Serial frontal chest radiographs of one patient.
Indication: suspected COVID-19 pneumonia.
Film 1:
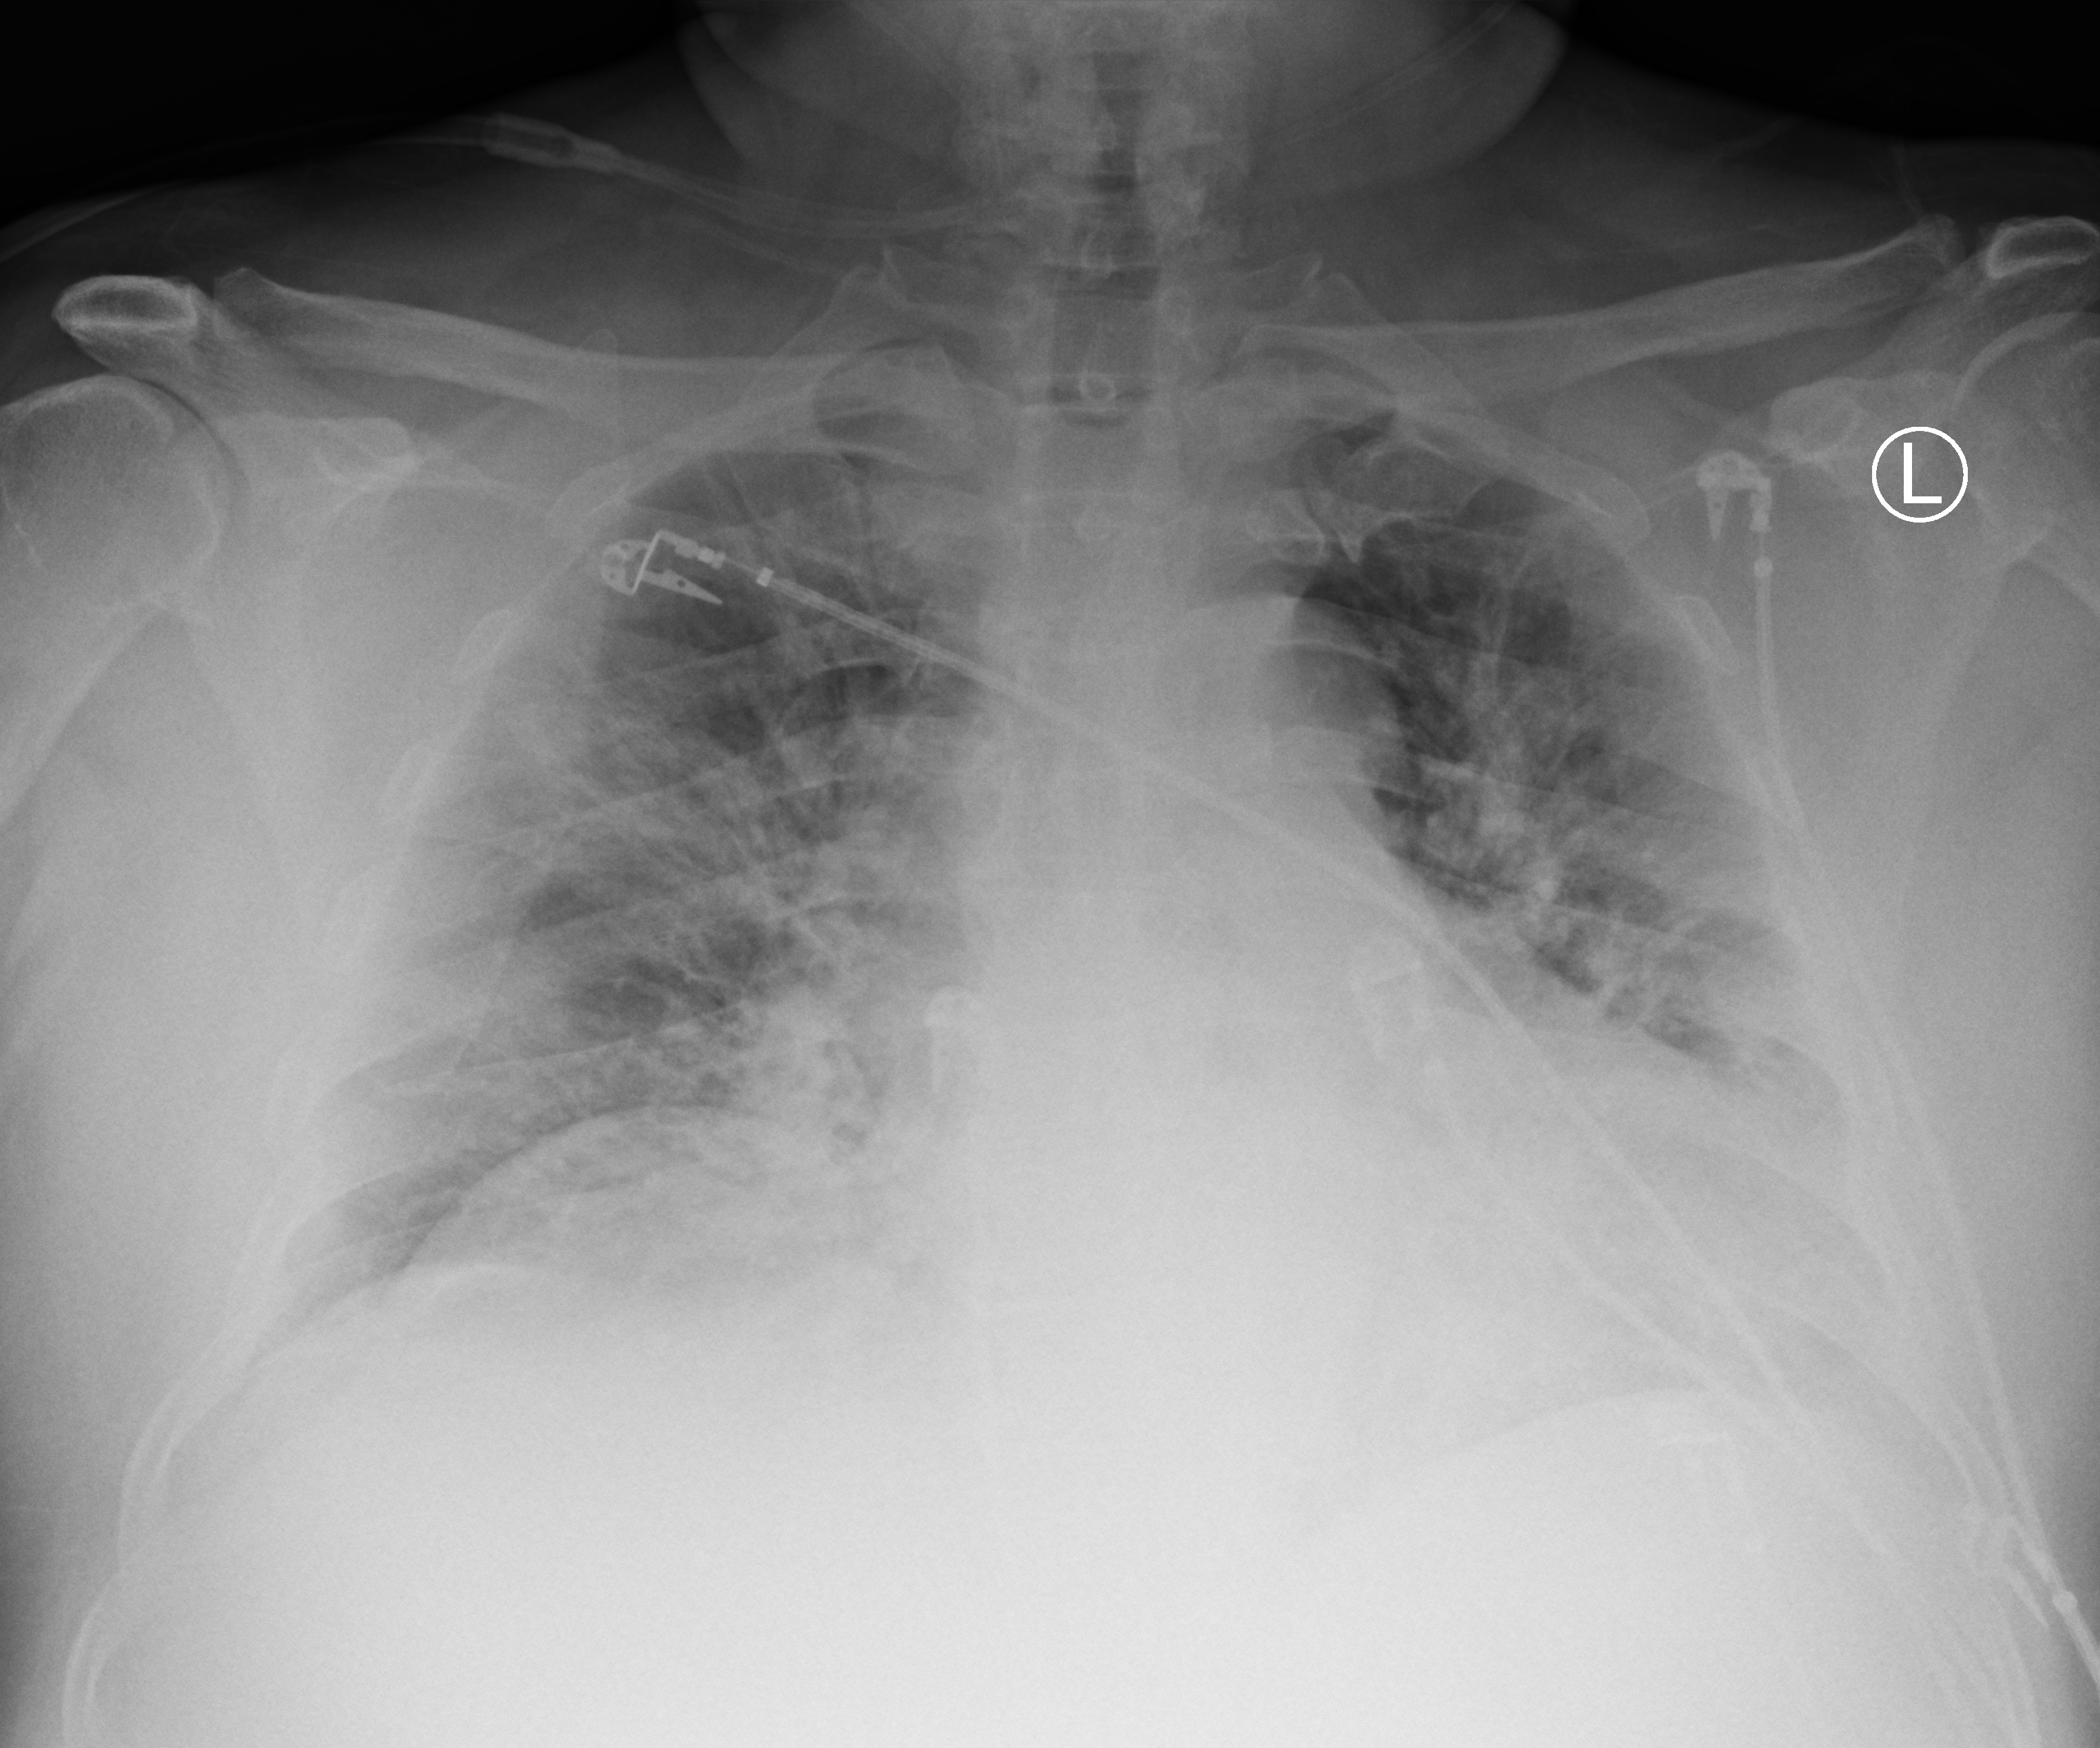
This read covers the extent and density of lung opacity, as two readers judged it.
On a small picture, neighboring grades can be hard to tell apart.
Right lung: one reader saw mixed opacity, mostly ground-glass, involving 51–75%; the other saw ground-glass opacity, involving 51–75%. Left lung: mixed opacity, mostly ground-glass, involving 25–75% (readers differ).
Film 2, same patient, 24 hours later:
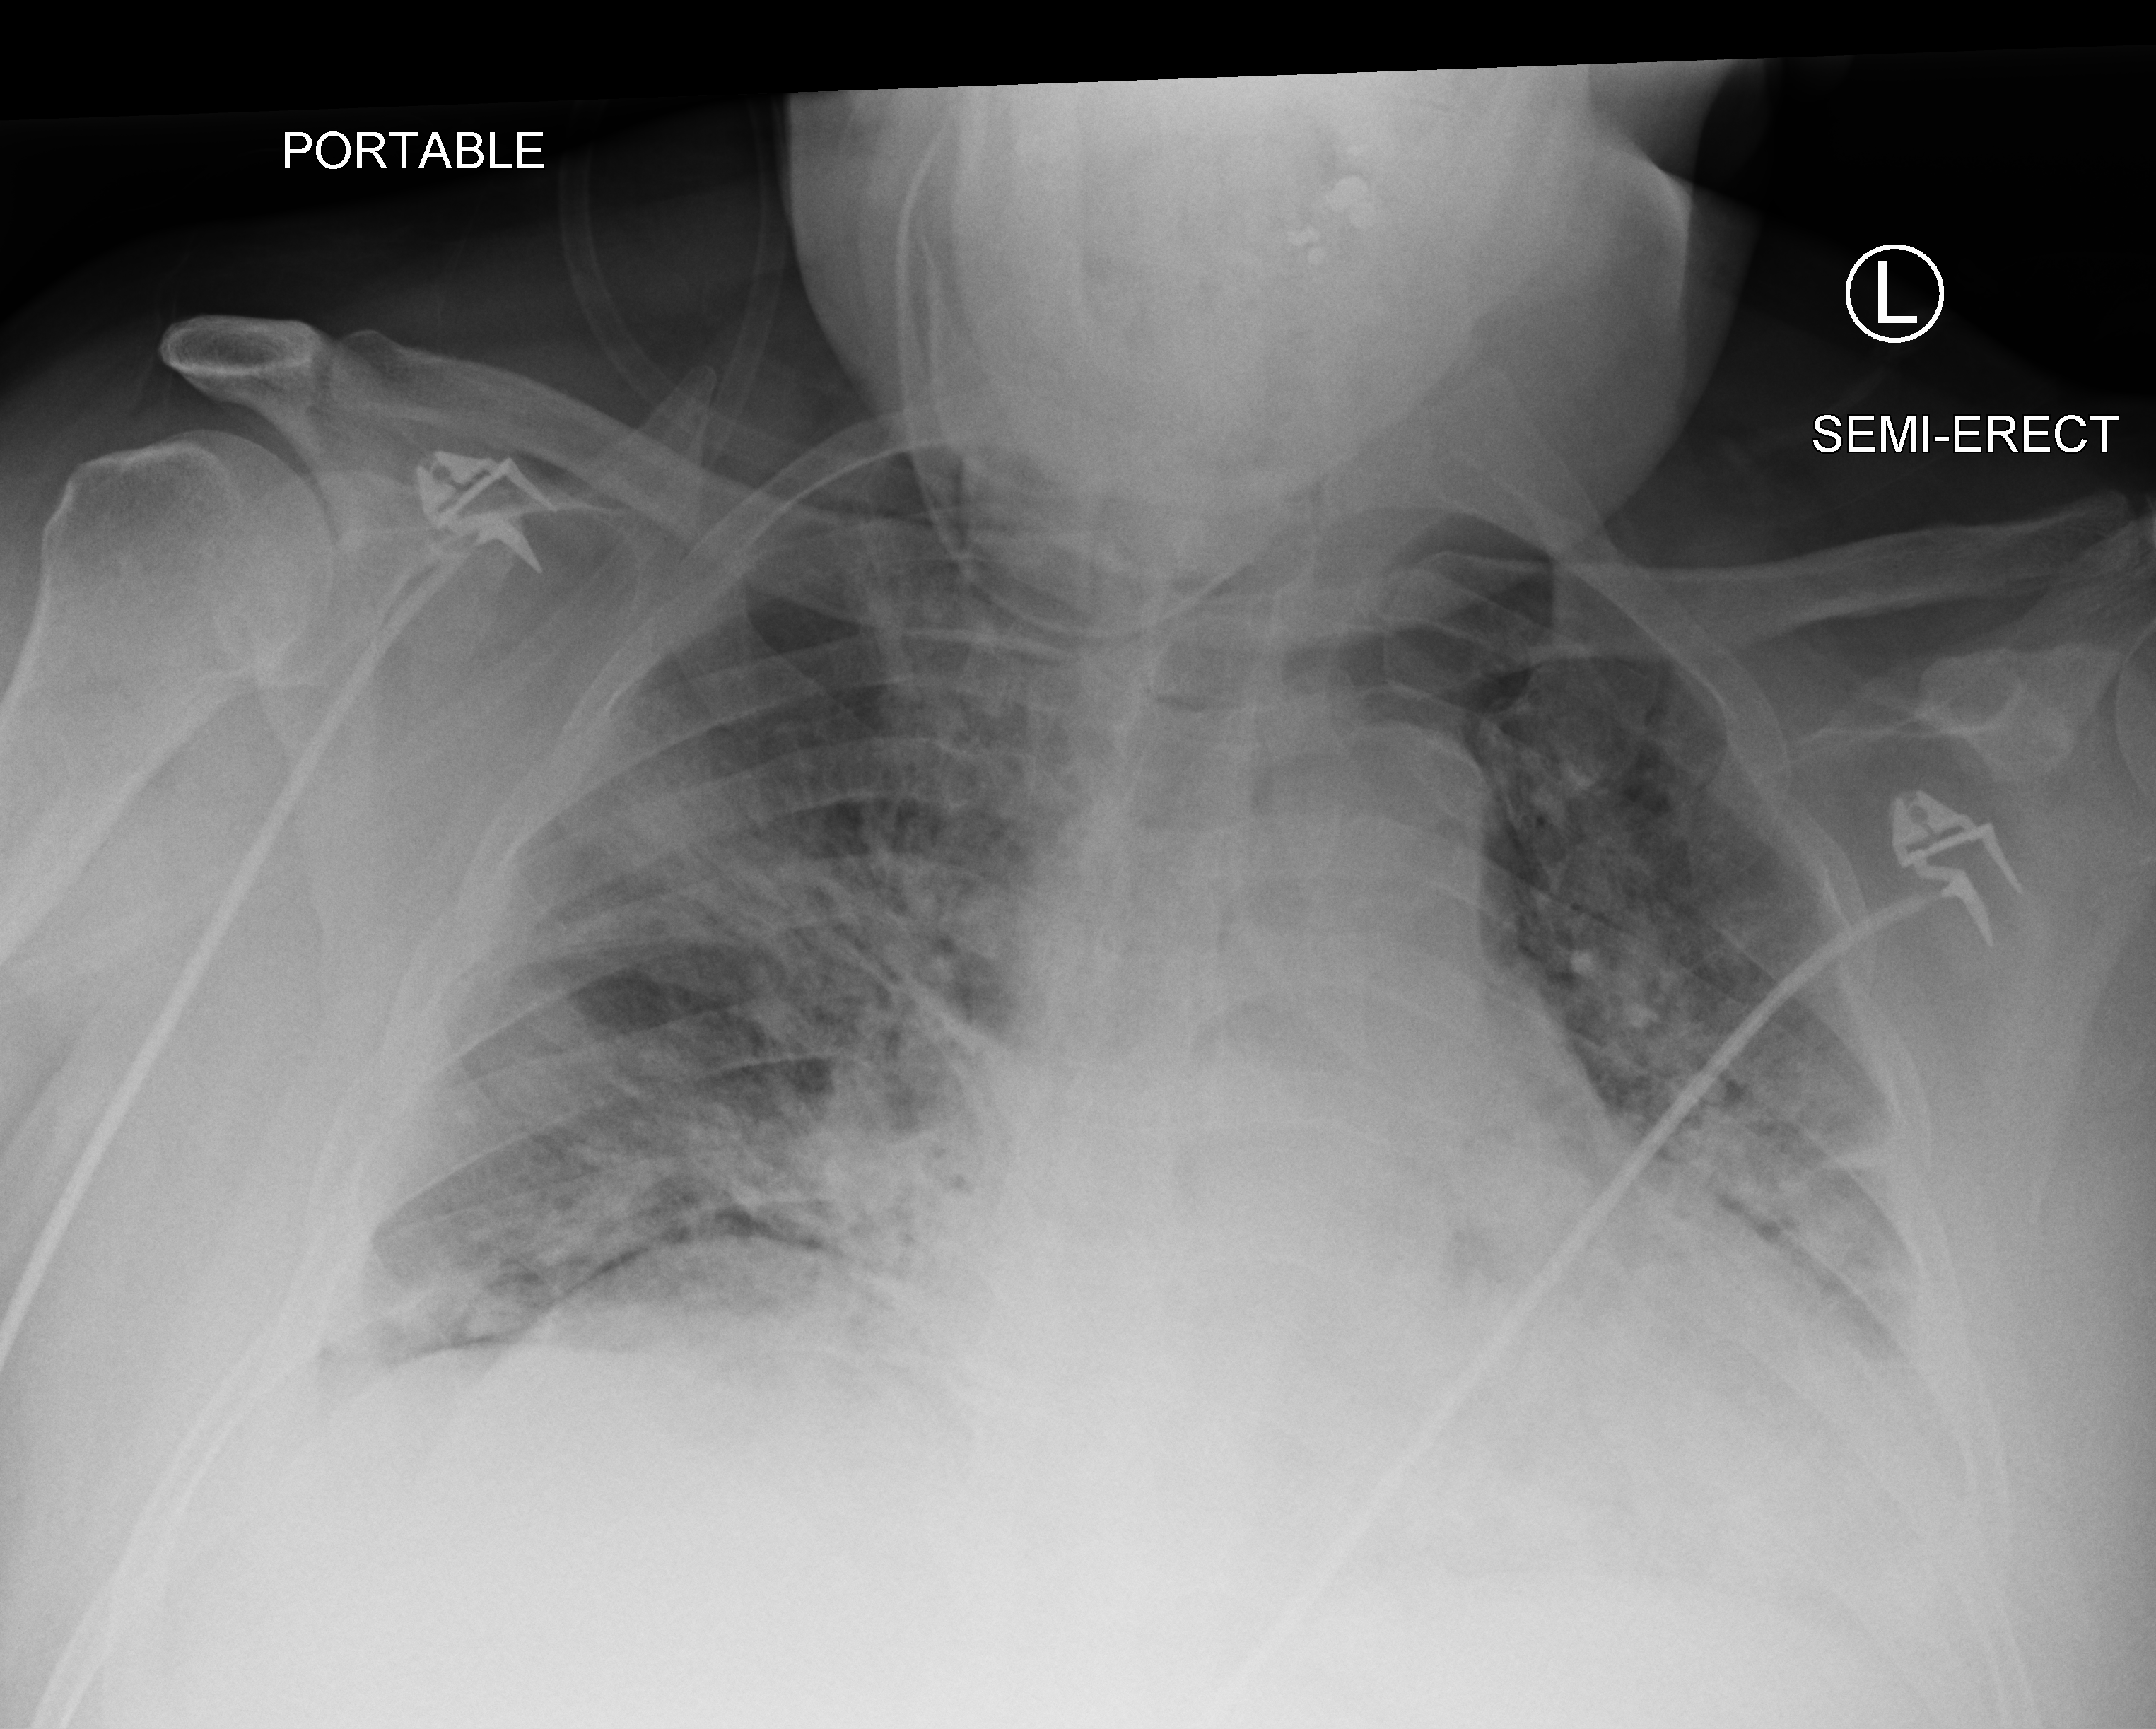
Right lung: mixed opacity, mostly ground-glass, involving 51–75%. Left lung: mixed opacity, mostly ground-glass, involving 25–75% (readers differ).
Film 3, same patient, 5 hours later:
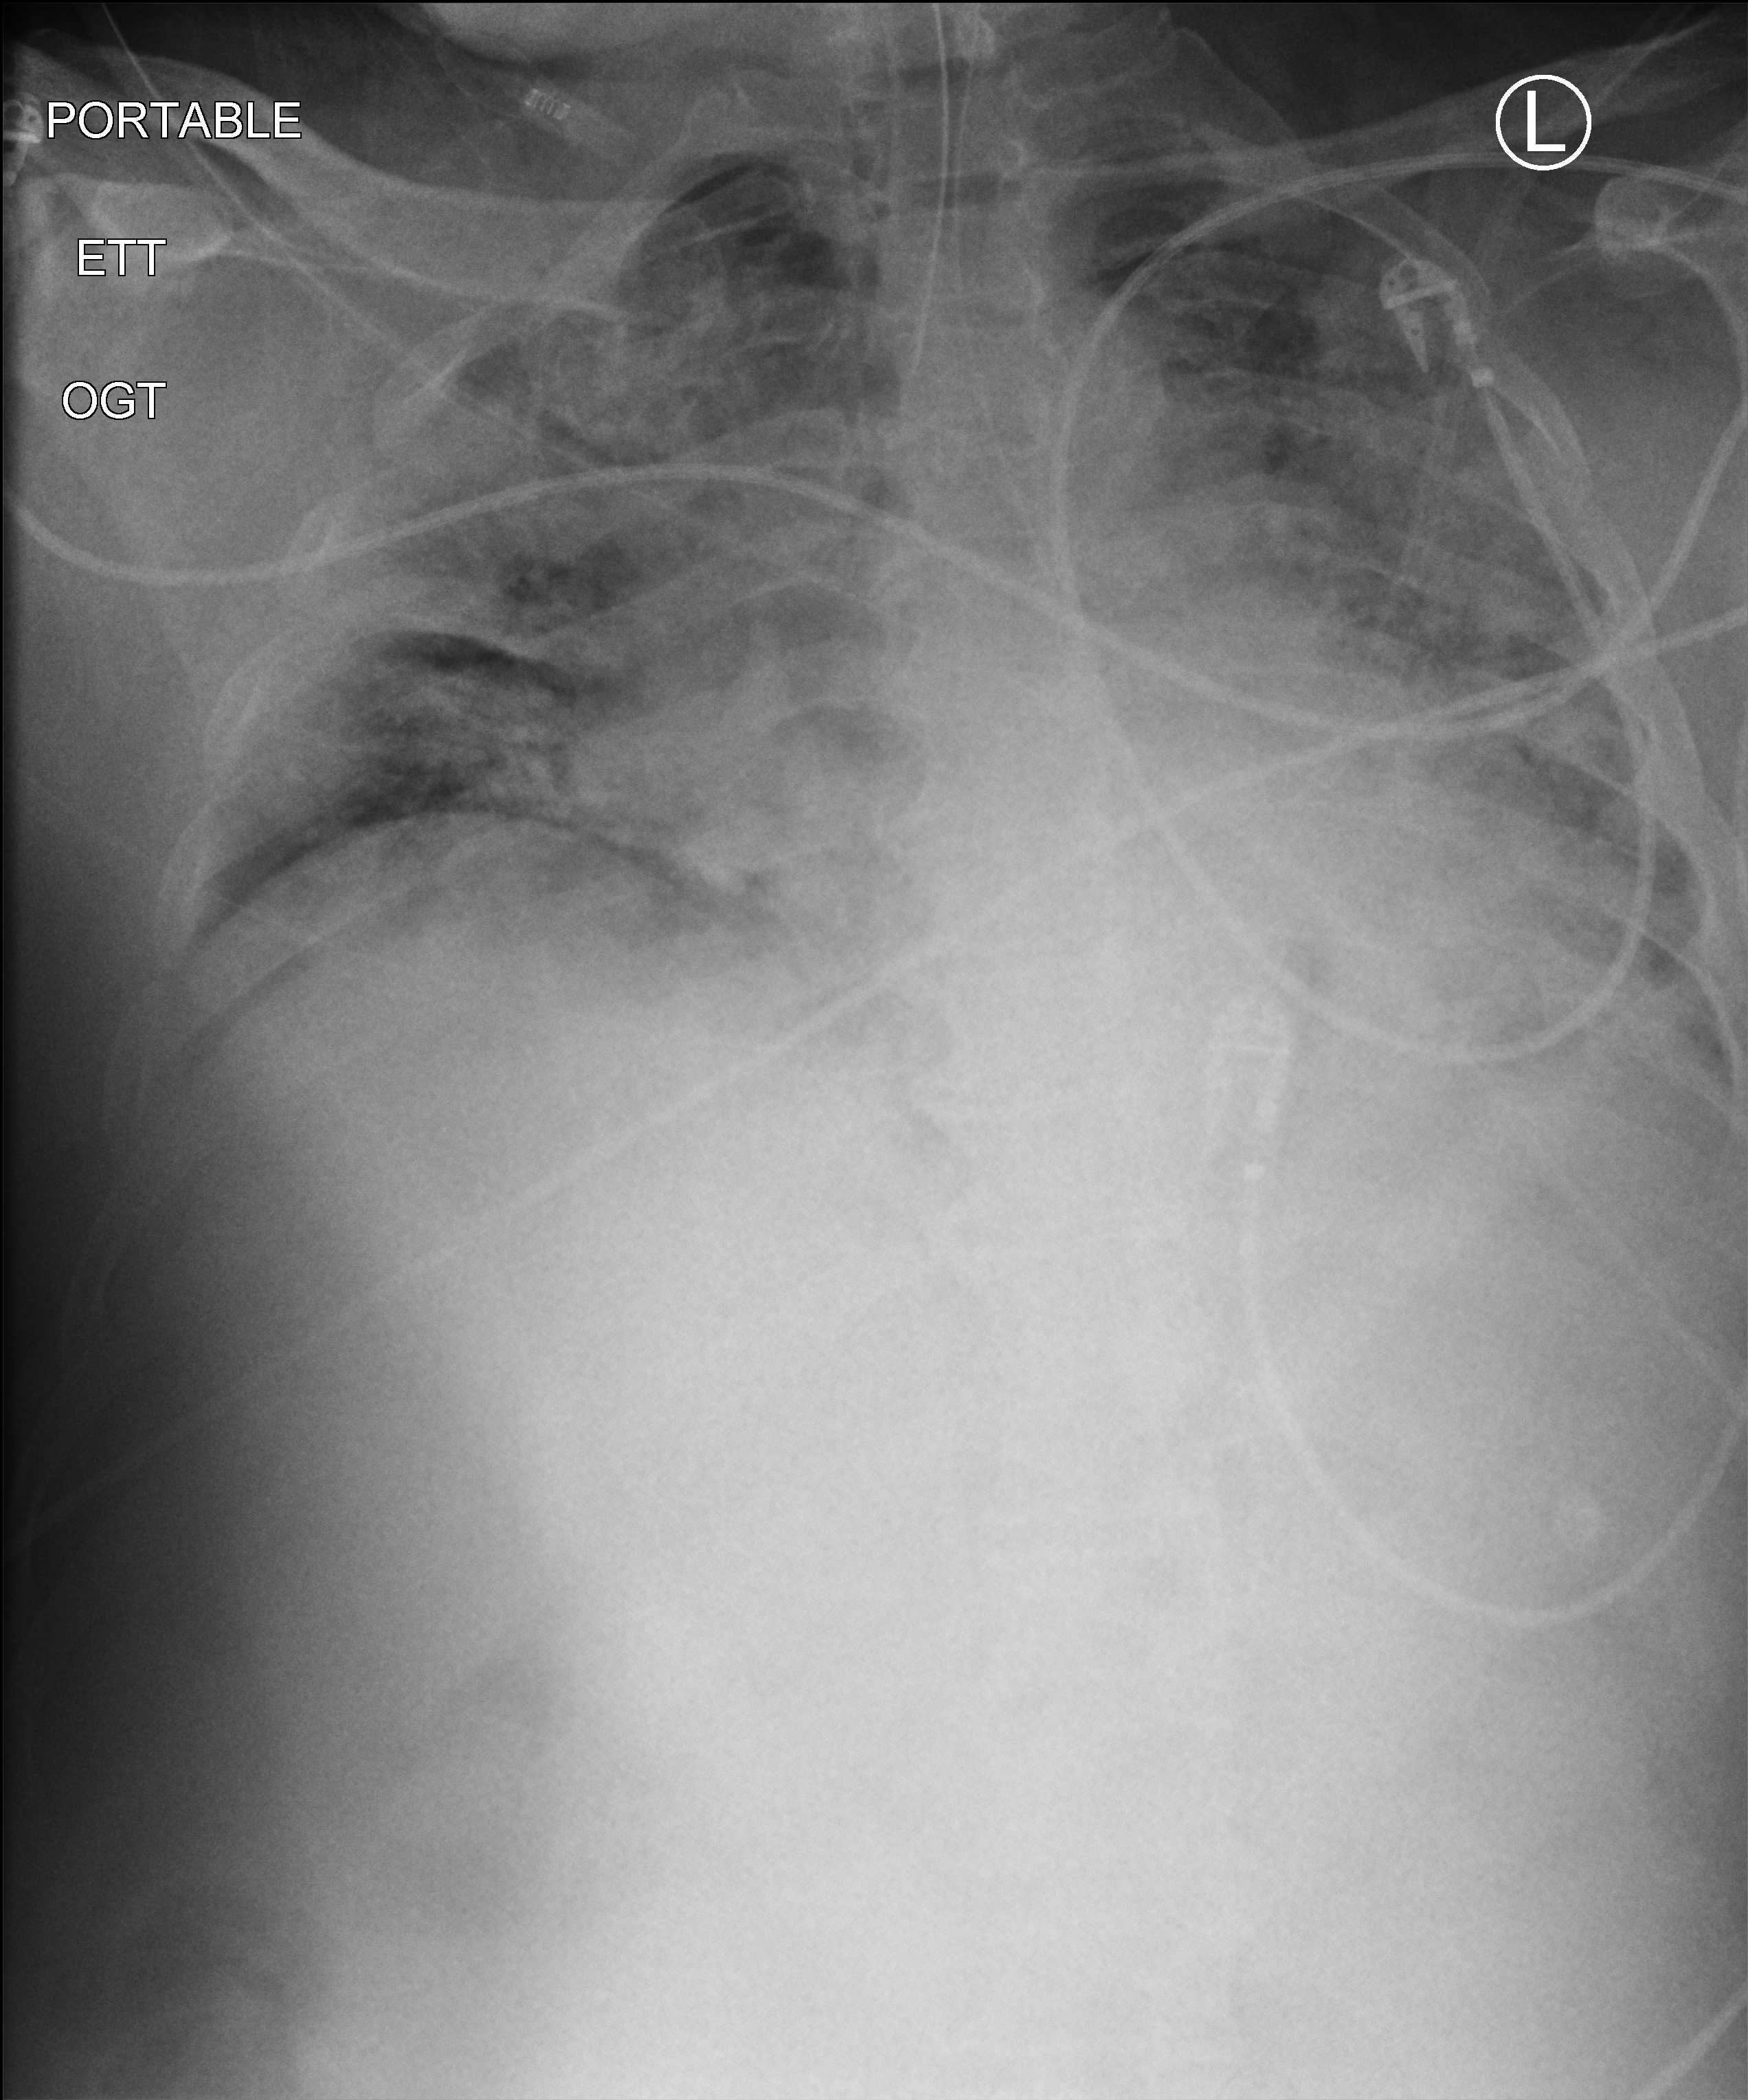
Right lung: one reader saw mixed opacity, mostly ground-glass, involving over 75%; the other saw mixed opacity, mostly consolidation, involving over 75%. Left lung: one reader saw mixed opacity, mostly ground-glass, involving over 75%; the other saw mixed opacity, mostly consolidation, involving over 75%.
From the first film to the last, mean total extent rose from 5.5 to 8 of 8.